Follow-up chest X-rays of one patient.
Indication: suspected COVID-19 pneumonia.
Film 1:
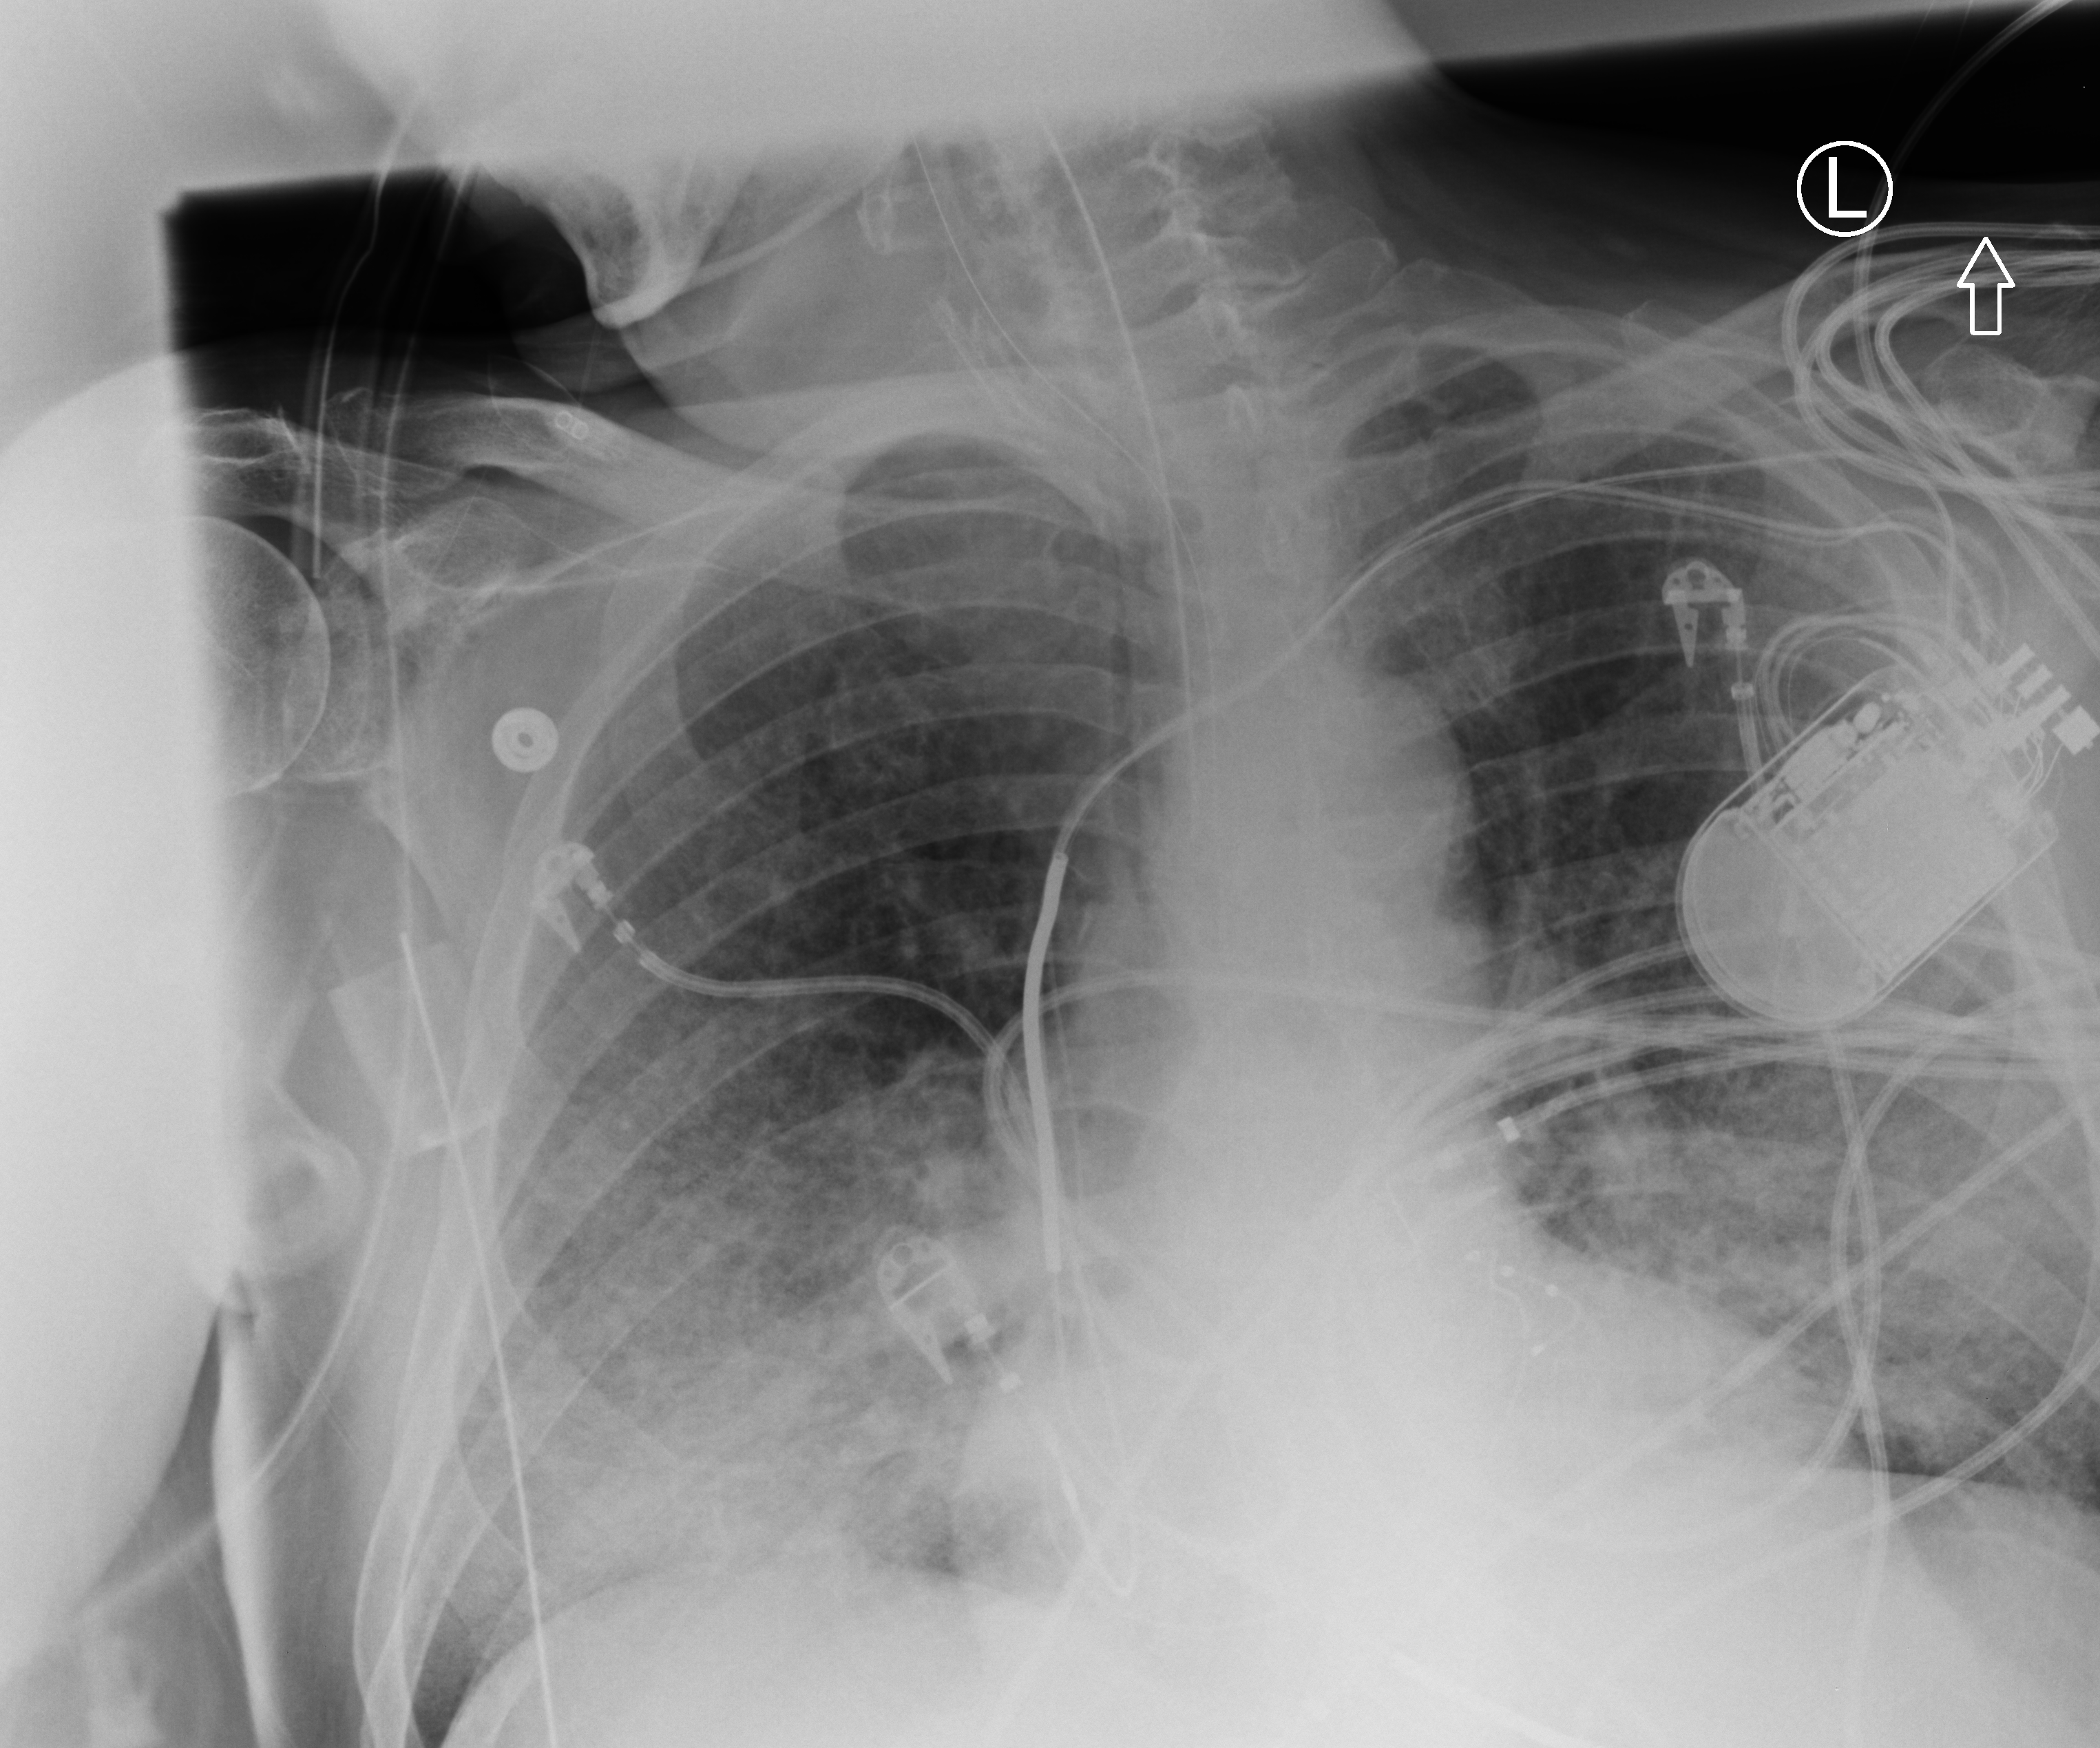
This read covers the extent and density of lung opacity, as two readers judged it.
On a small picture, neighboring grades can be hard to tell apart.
Right lung: mixed opacity, mostly consolidation, involving 25–75% (readers differ). Left lung: mixed opacity, mostly consolidation, involving 25–75% (readers differ).
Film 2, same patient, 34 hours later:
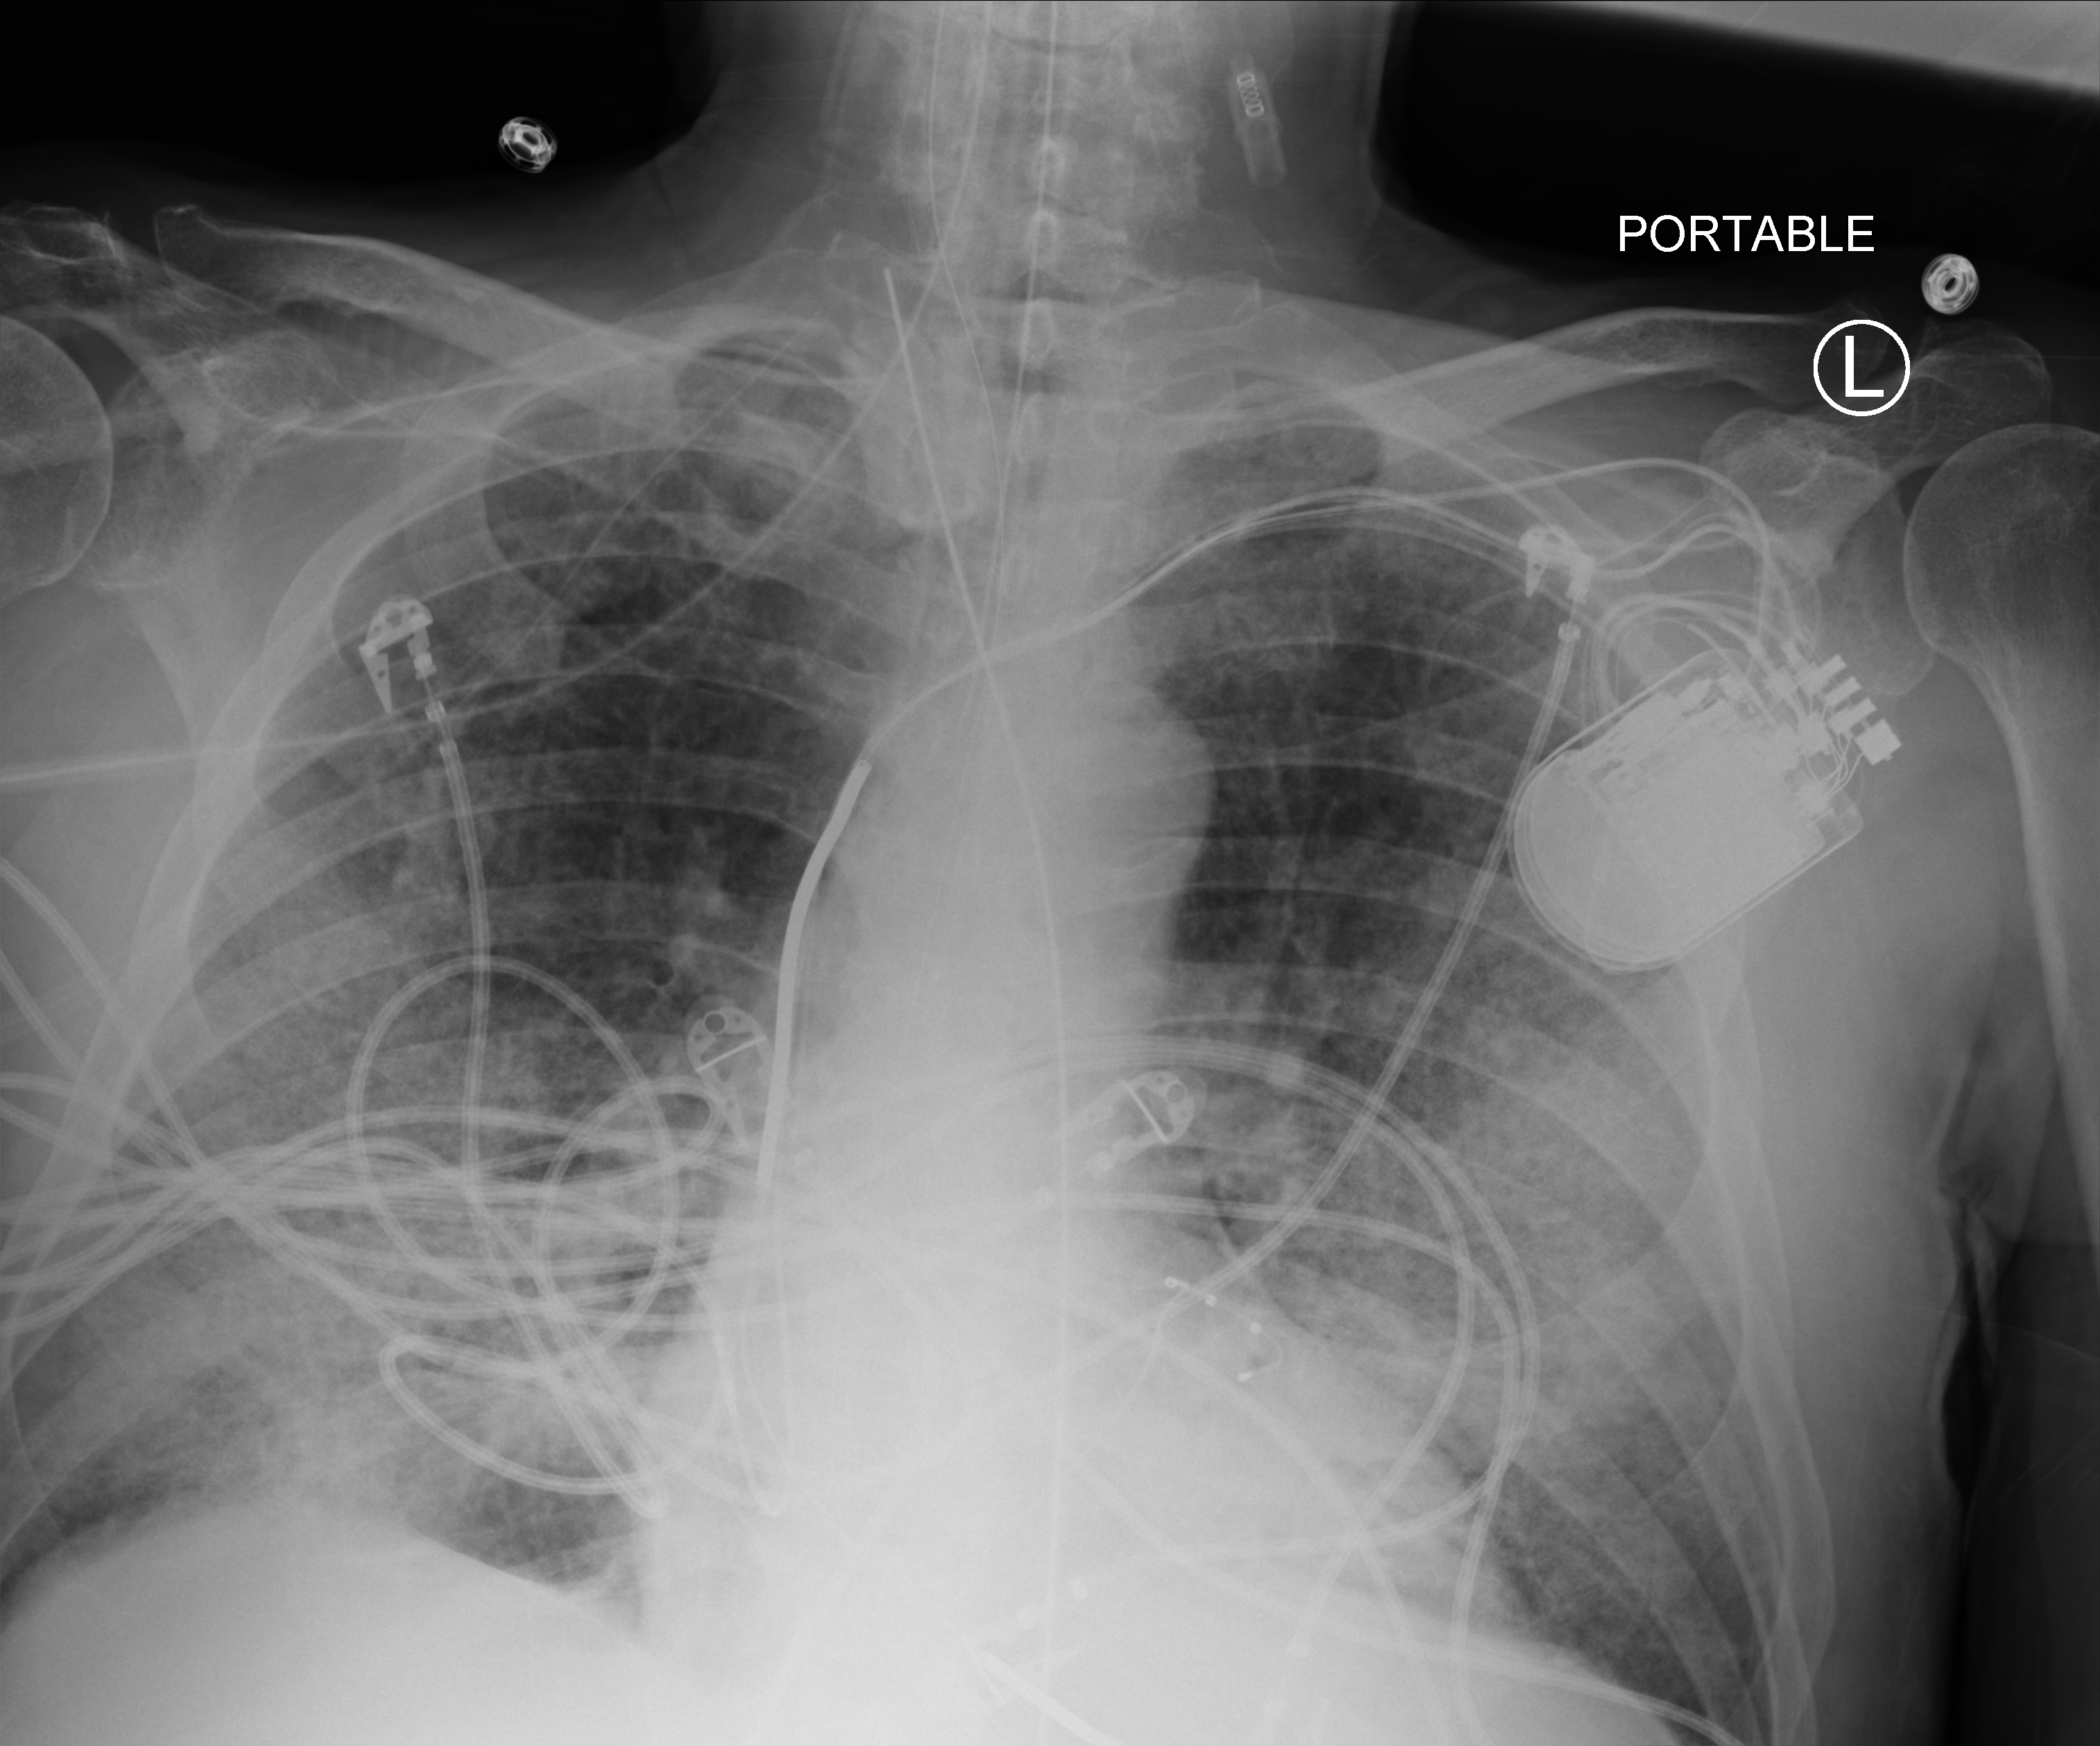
Right lung: mixed opacity, mostly consolidation, involving 25–75% (readers differ). Left lung: mixed opacity, mostly consolidation, involving 51–75%.
Mean total extent rose from 5 of 8 on the first film to 5.5 on the last.